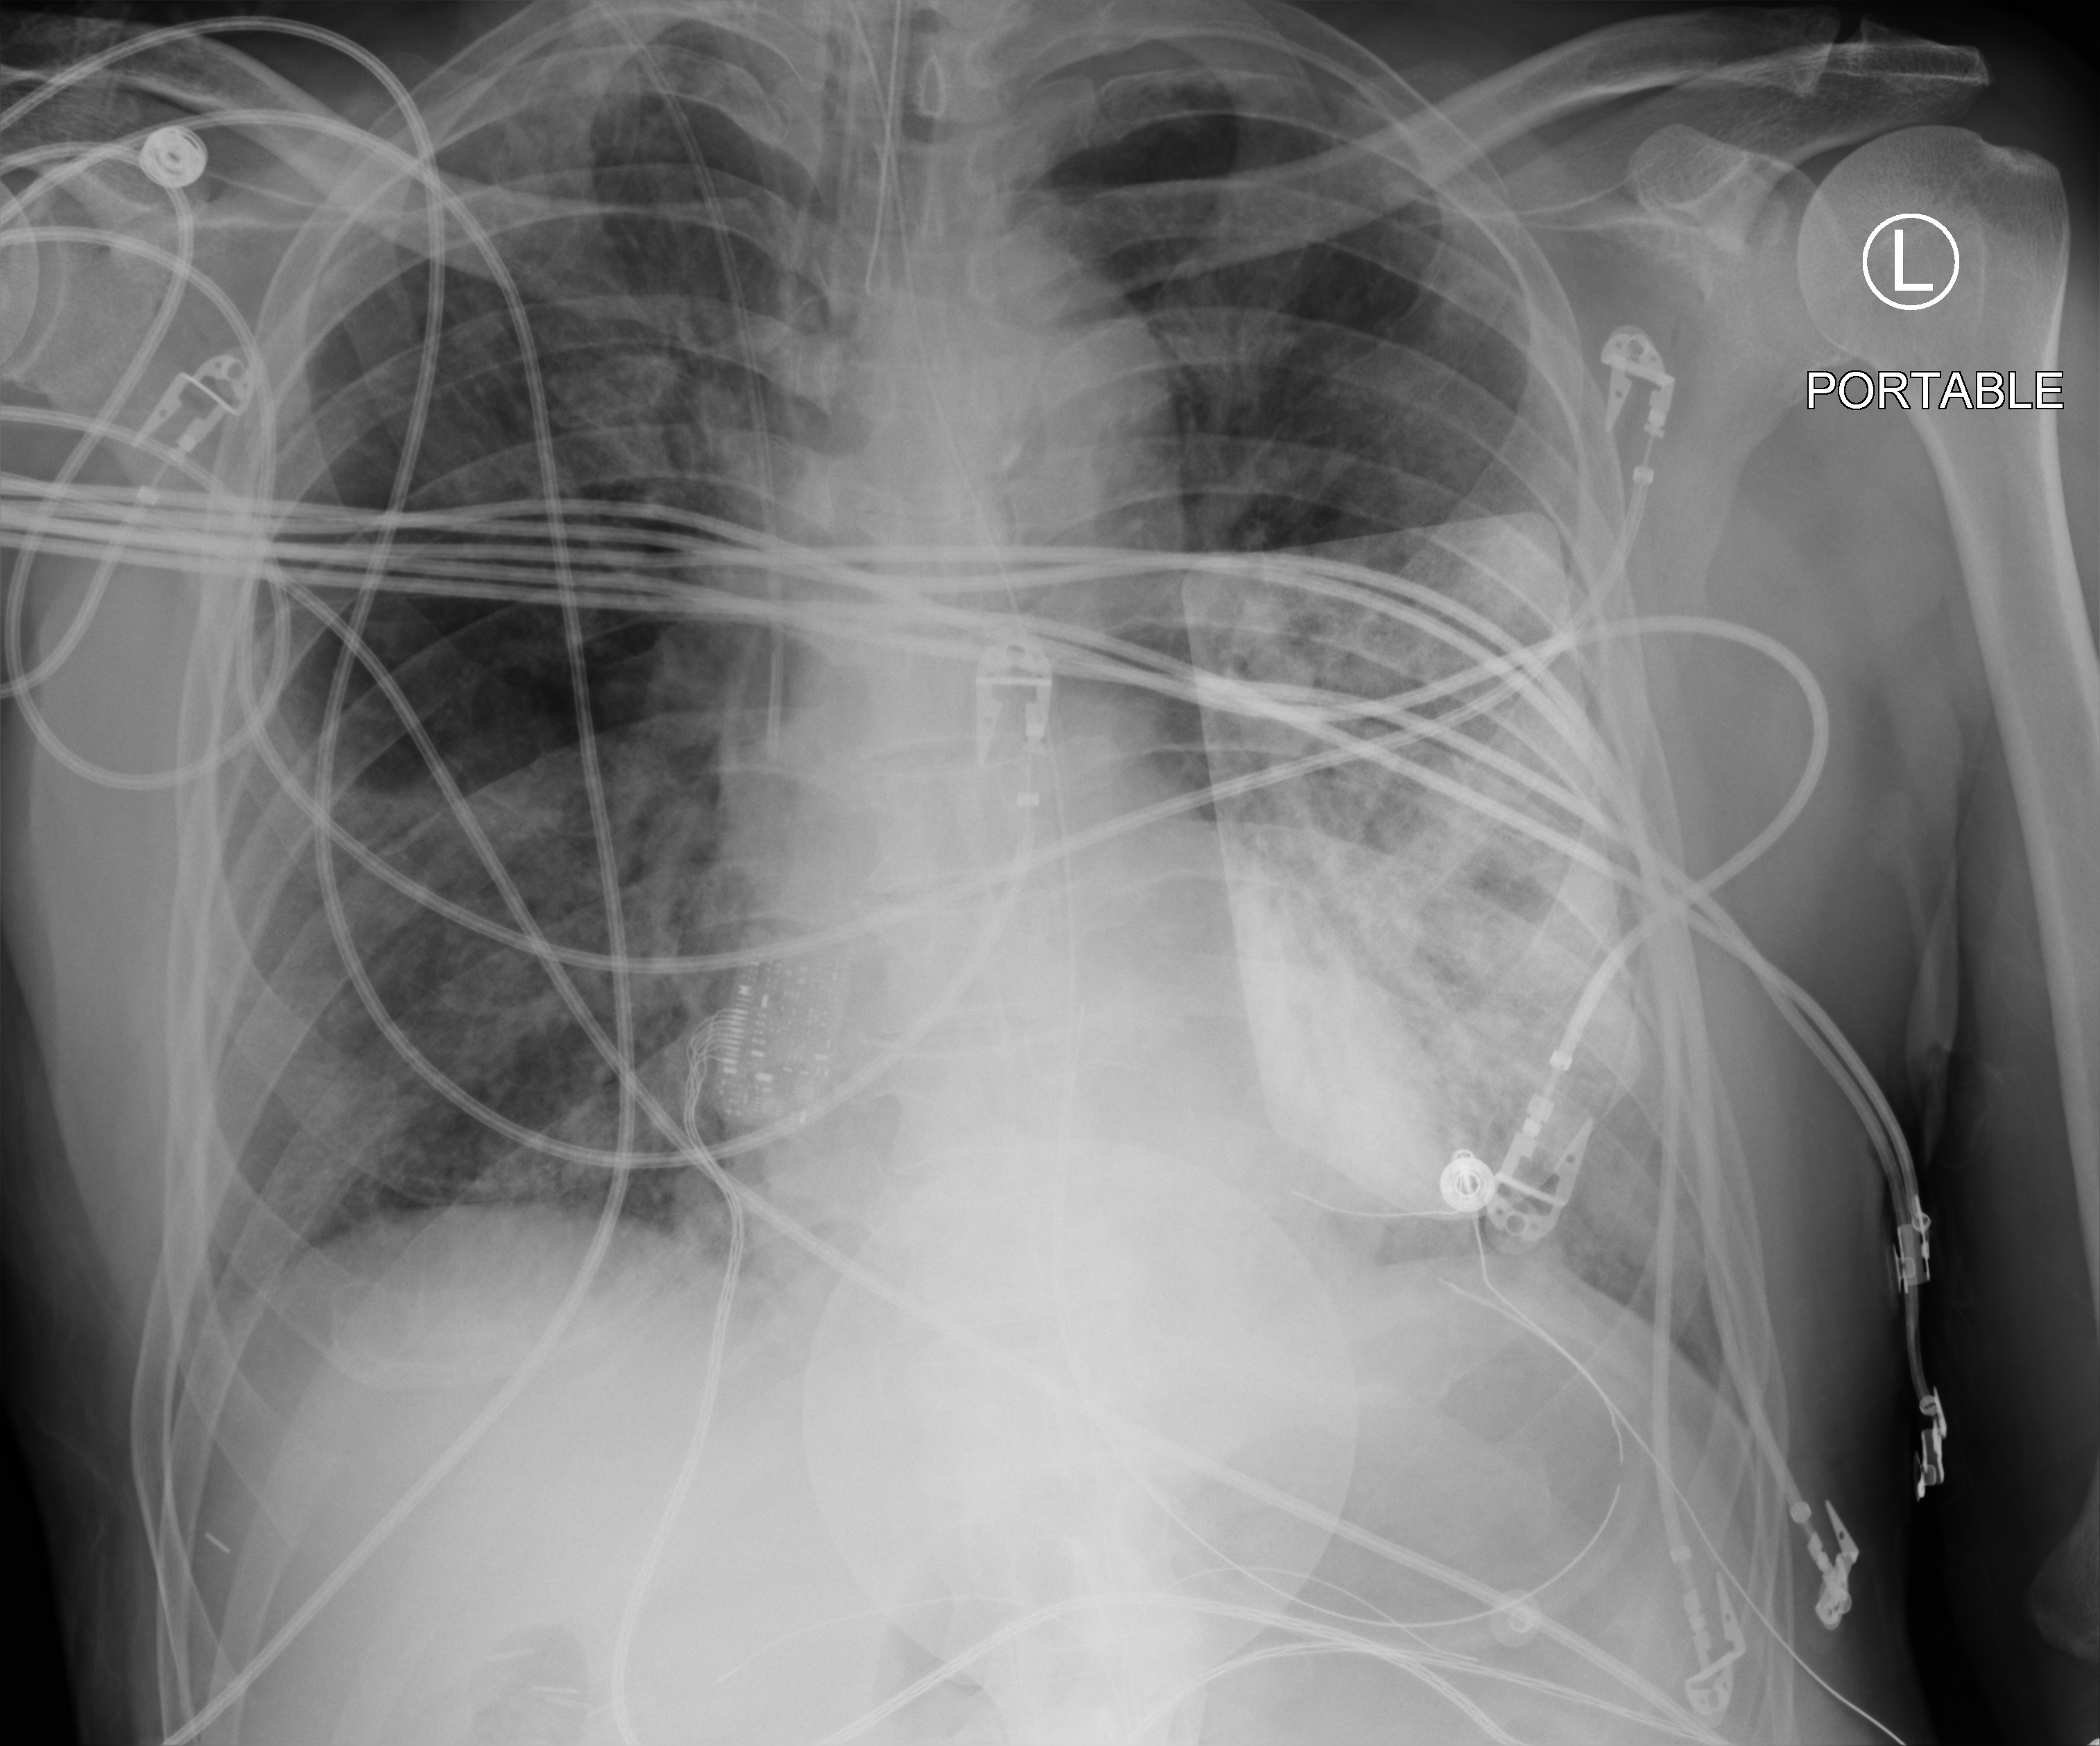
Frontal chest film.
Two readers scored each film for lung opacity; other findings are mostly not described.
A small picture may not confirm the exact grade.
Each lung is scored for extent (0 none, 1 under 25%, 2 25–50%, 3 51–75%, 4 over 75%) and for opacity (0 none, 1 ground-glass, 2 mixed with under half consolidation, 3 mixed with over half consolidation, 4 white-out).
Reader 1: extent right 3, left 2 (total 5); opacity right 1, left 2 (total 3).
Reader 2: extent right 4, left 3 (total 7); opacity right 1, left 2 (total 3).